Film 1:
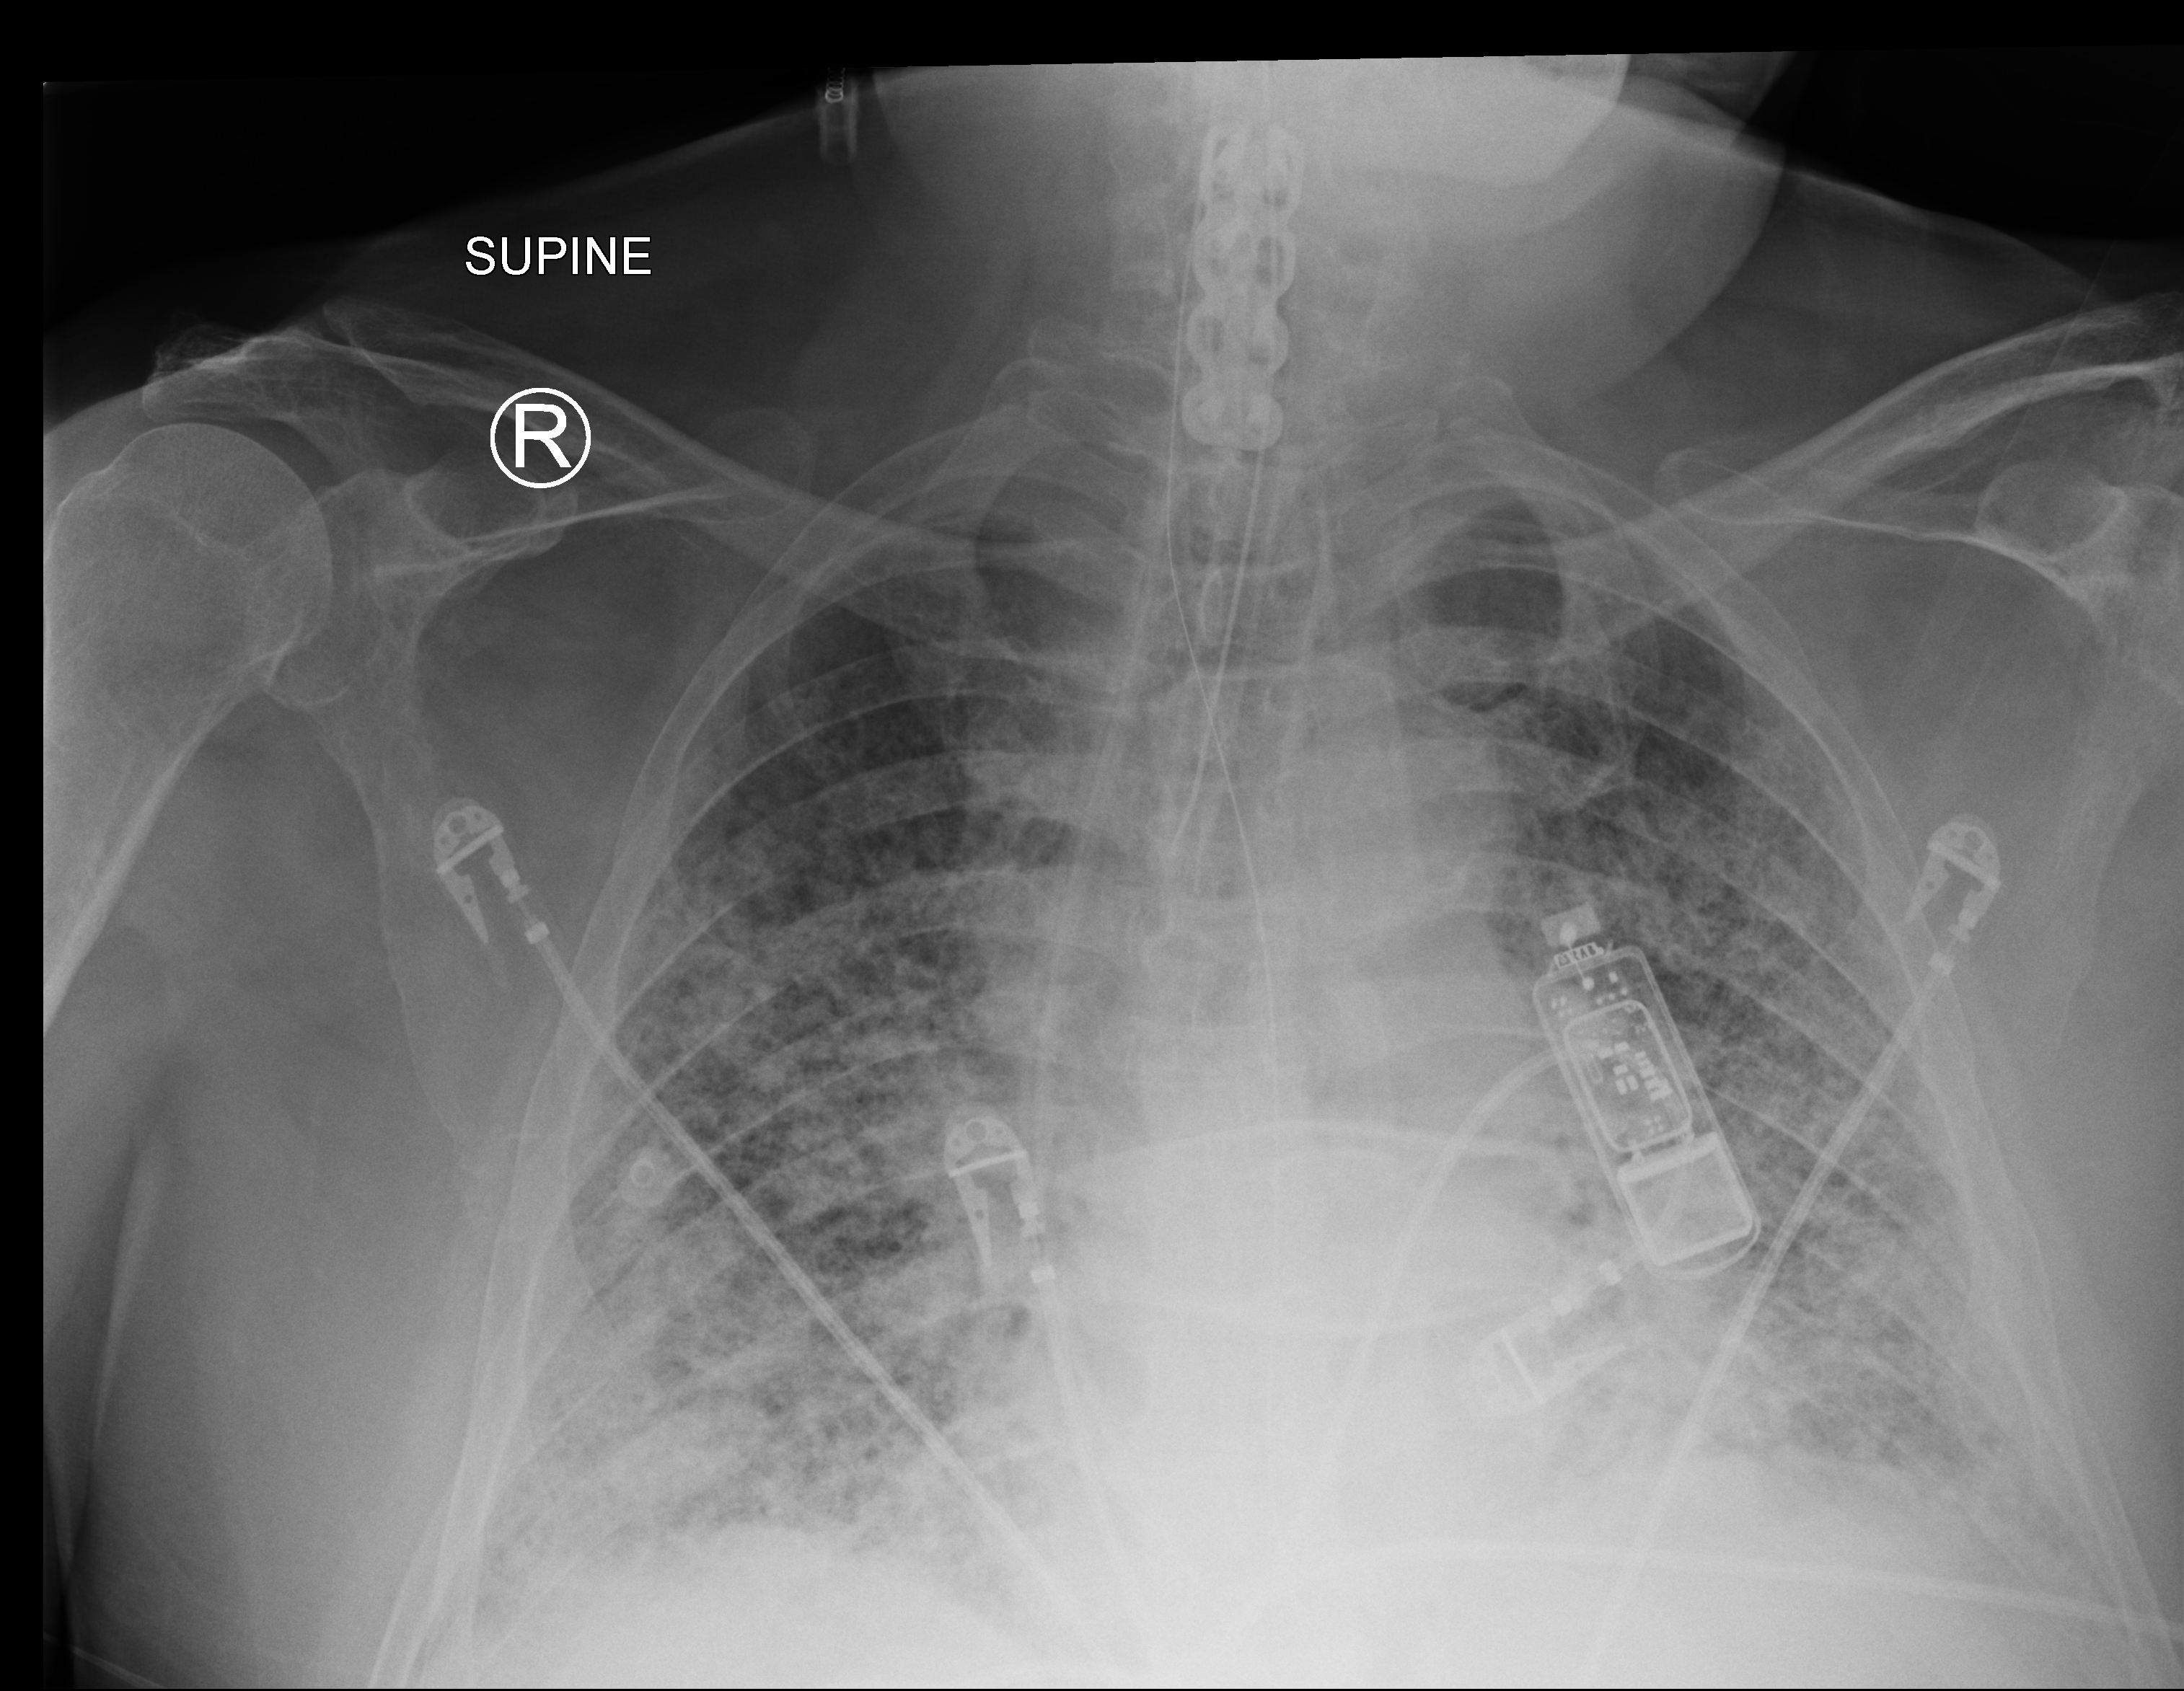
Frontal chest radiograph.
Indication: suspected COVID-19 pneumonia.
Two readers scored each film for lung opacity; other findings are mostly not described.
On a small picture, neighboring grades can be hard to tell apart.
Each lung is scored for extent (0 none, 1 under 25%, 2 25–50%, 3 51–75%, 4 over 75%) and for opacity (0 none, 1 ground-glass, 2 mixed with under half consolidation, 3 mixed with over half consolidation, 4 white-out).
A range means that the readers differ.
Right lung extent 4, opacity 1; left lung extent 4, opacity 1. Mean totals: extent 8 of 8, opacity 2 of 8.
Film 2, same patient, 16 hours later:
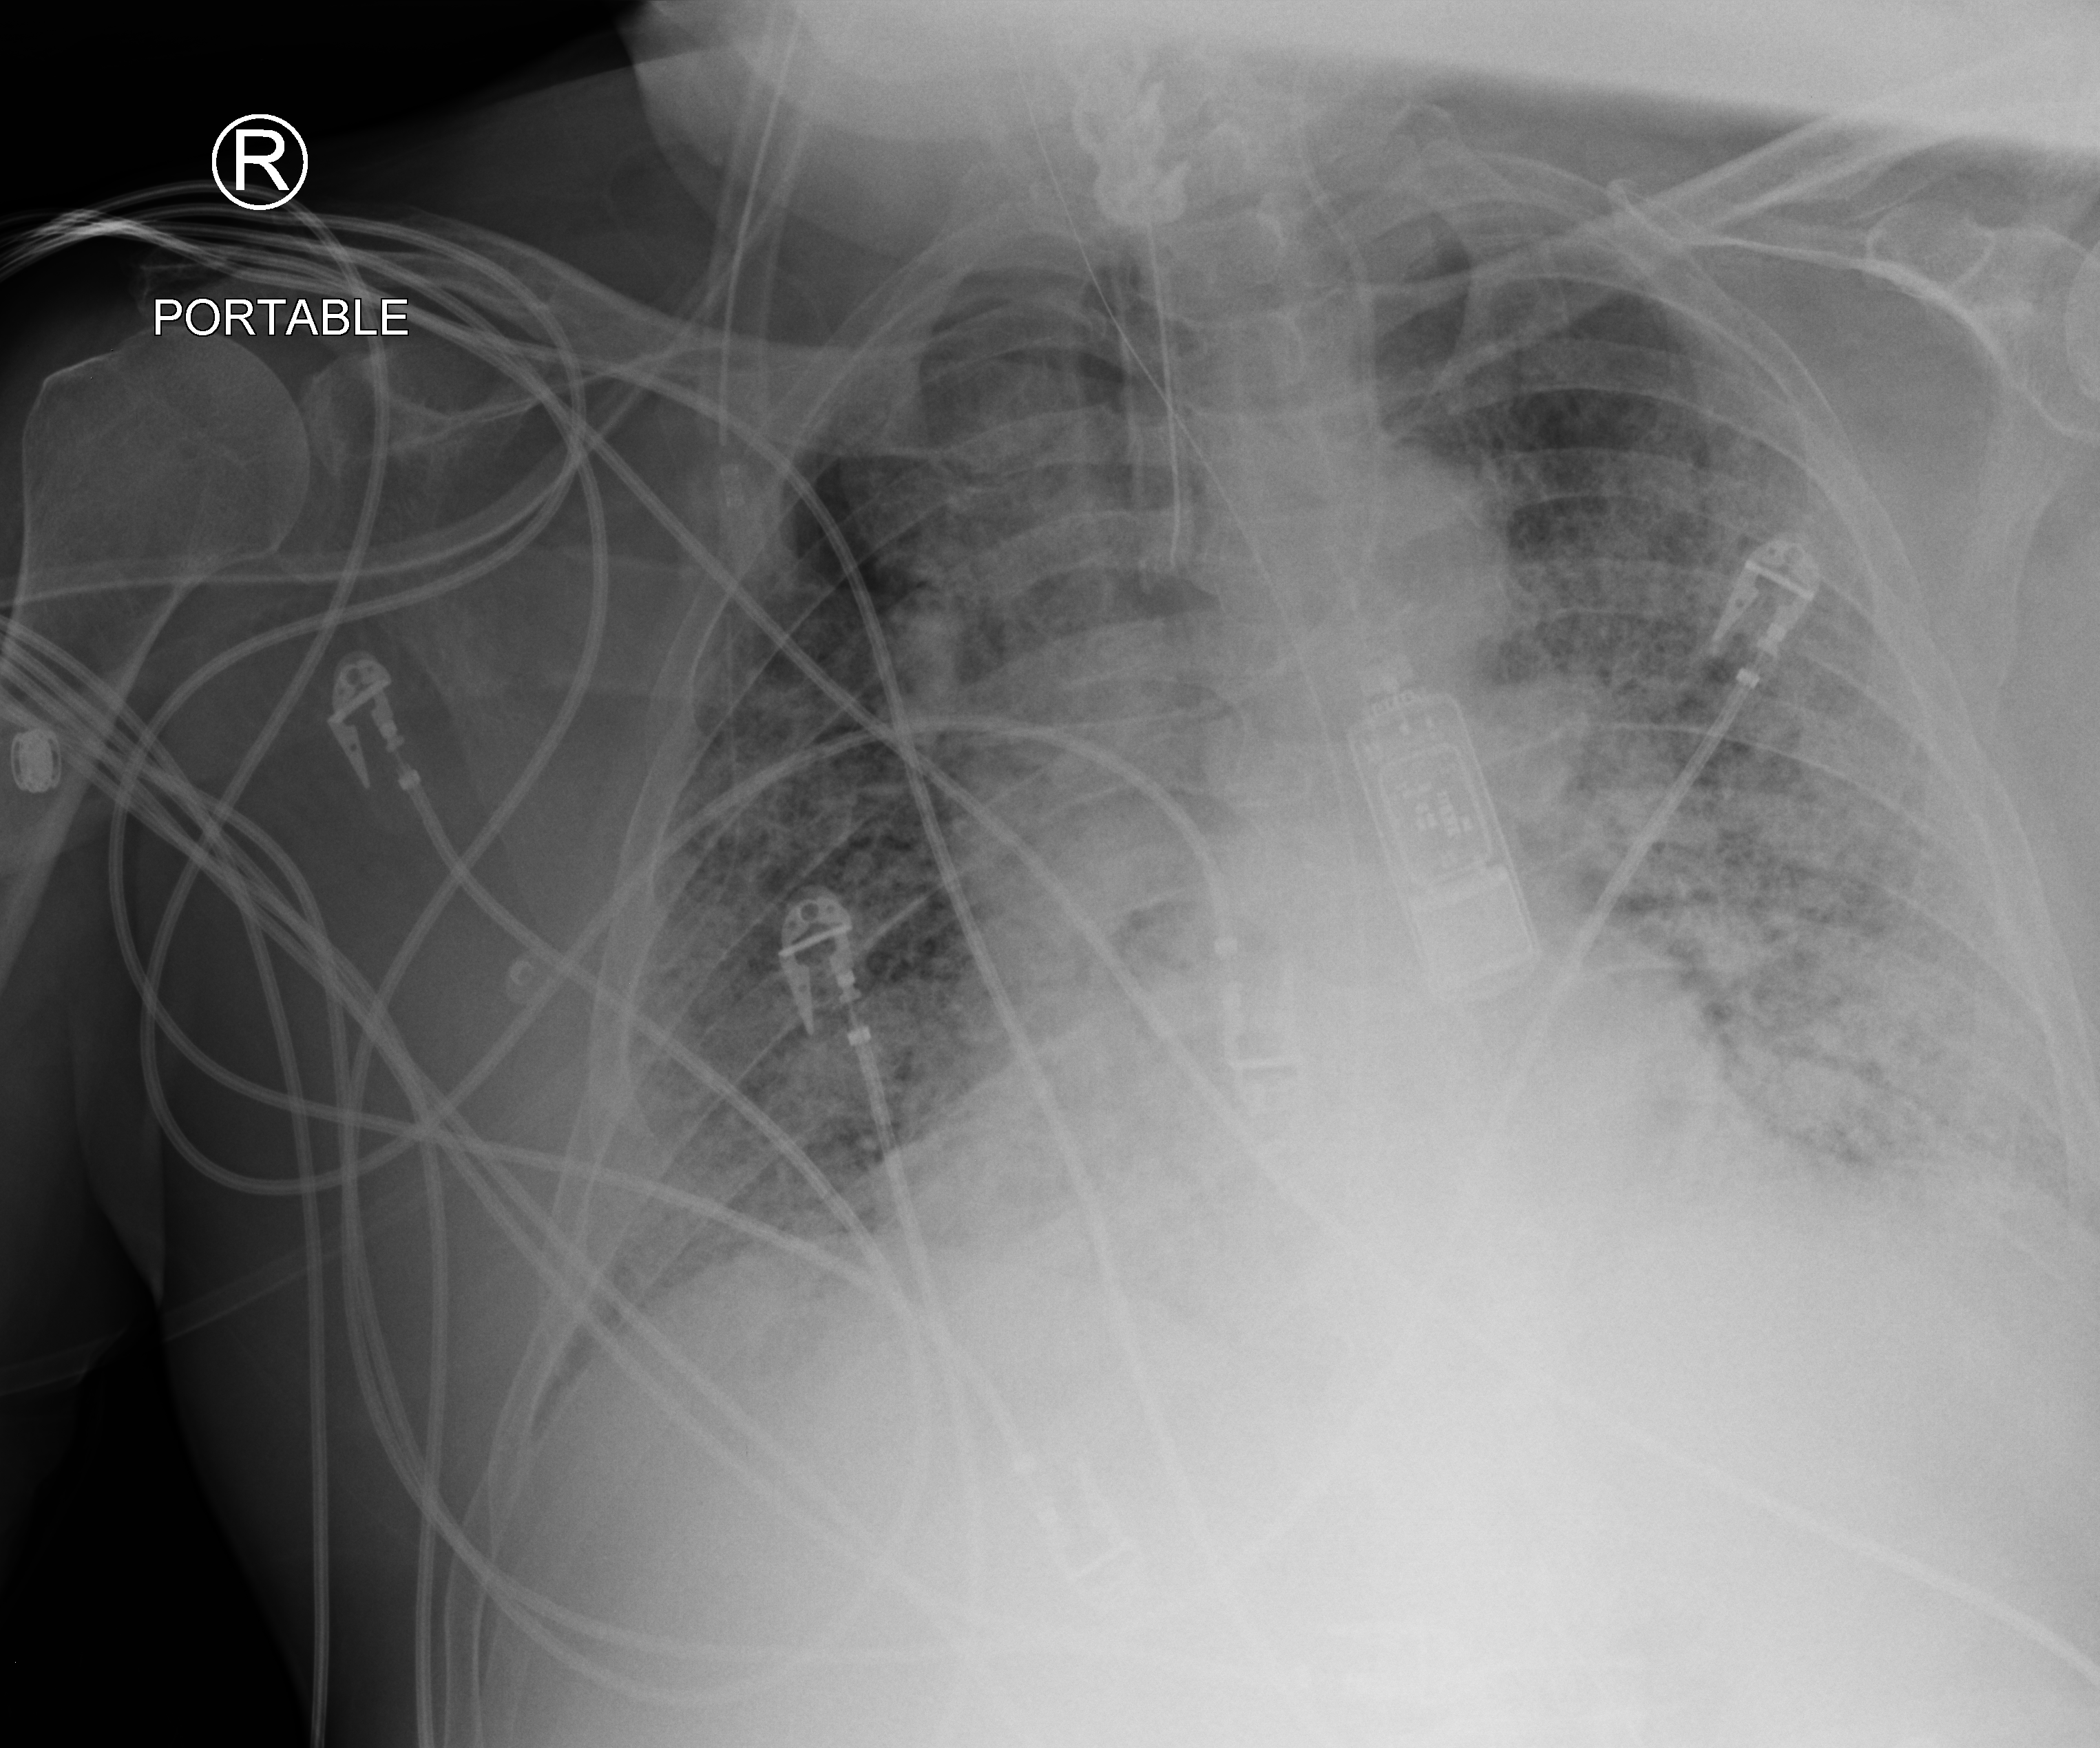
Right lung extent 4, opacity 1; left lung extent 4, opacity 1. Mean totals: extent 8 of 8, opacity 2 of 8.
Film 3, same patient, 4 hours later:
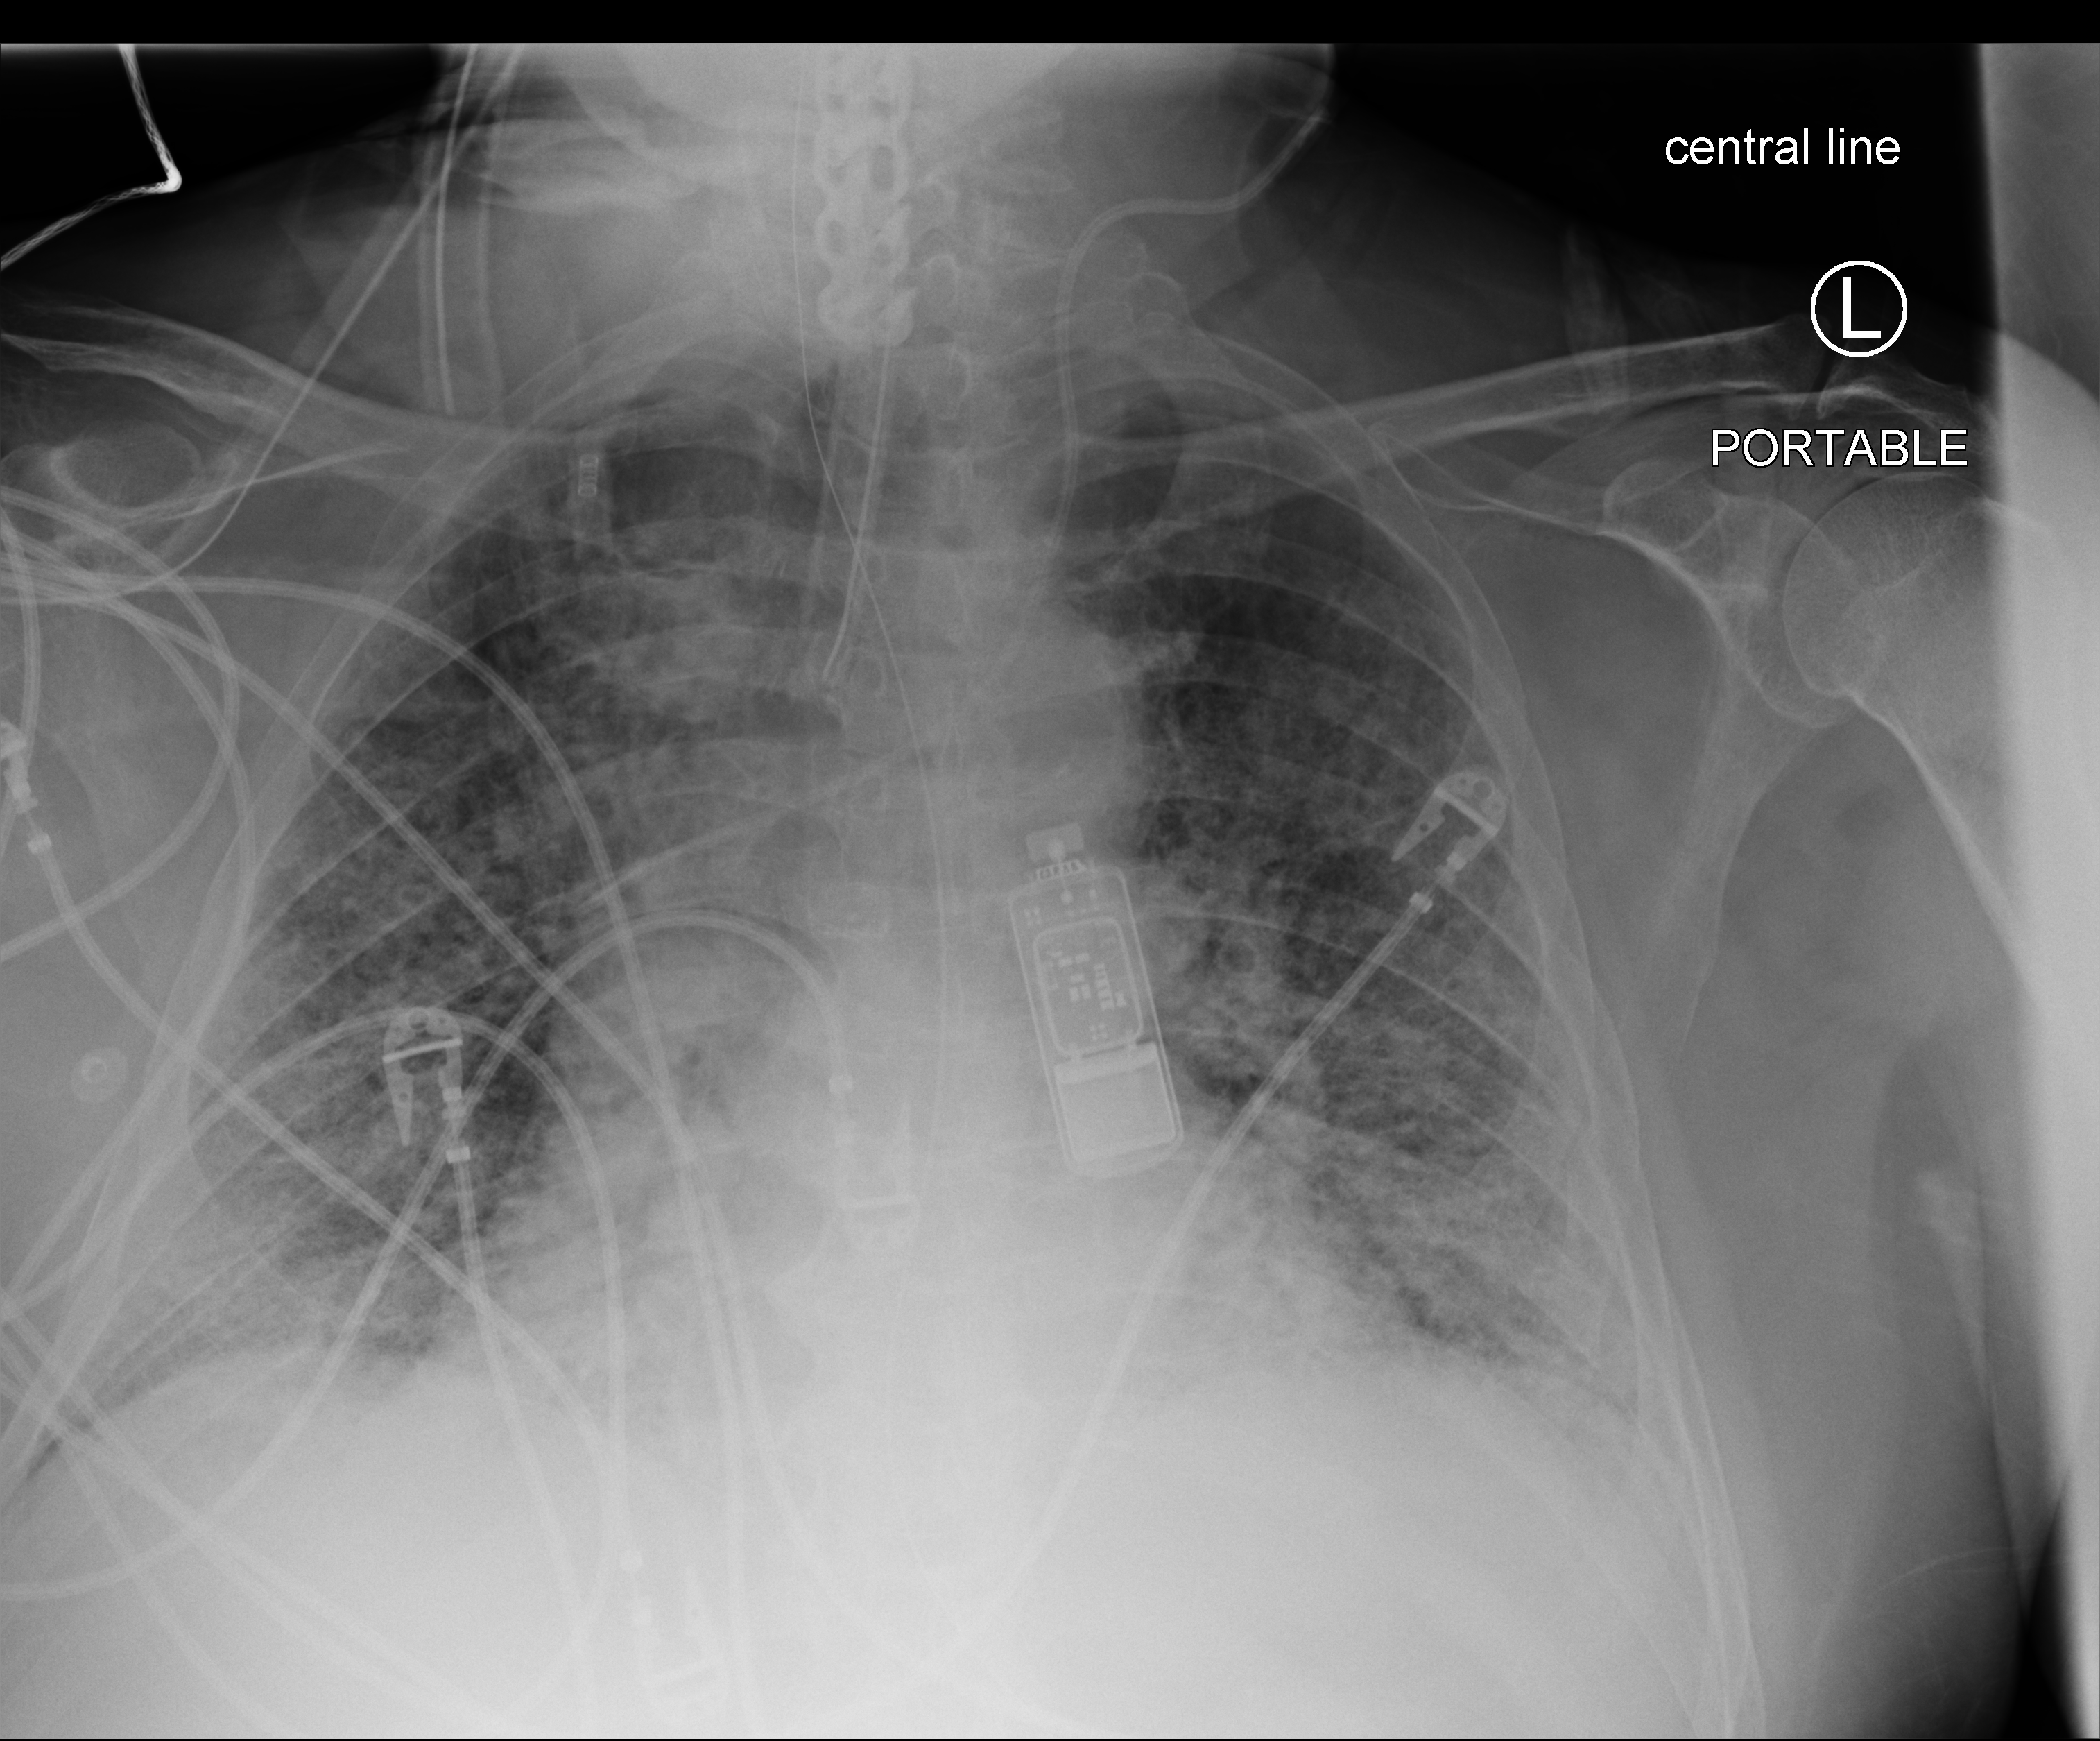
Right lung extent 4, opacity 1; left lung extent 4, opacity 1. Mean totals: extent 8 of 8, opacity 2 of 8.
Mean total extent is 8 of 8 on both the first and the last film.